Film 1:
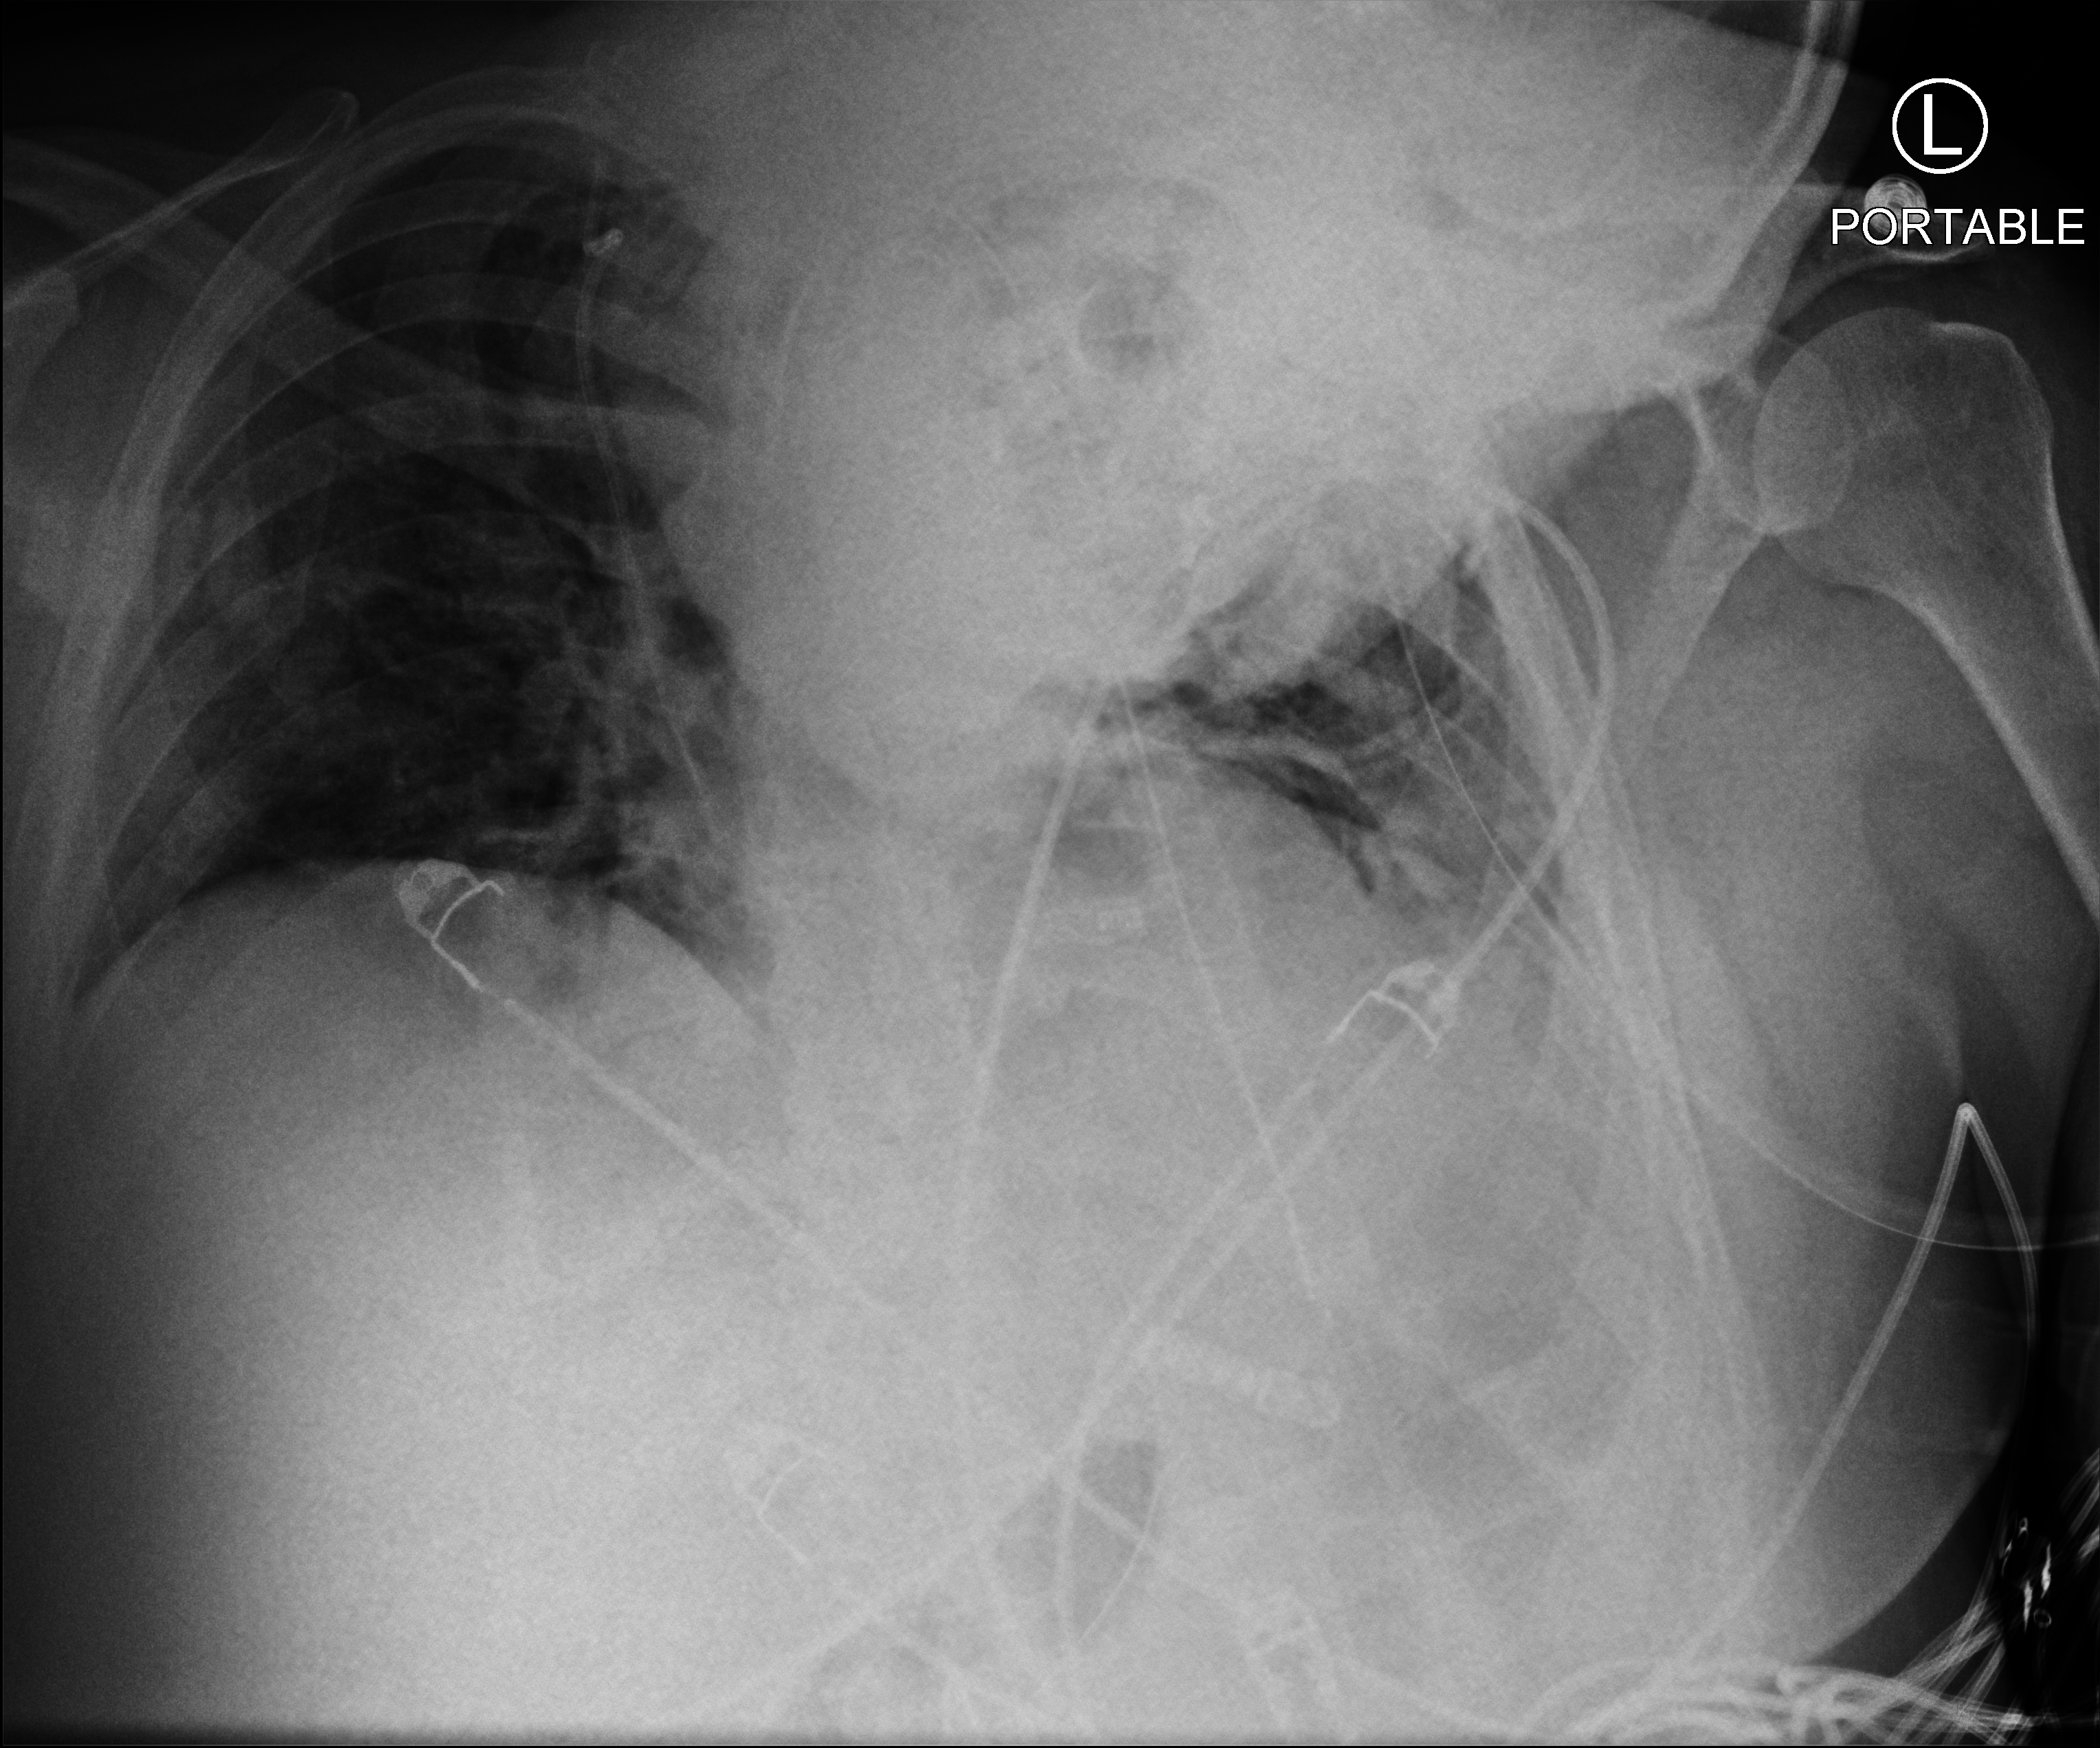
Chest X-ray, frontal view.
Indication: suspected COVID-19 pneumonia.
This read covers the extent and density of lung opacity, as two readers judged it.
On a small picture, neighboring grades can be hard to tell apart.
Right lung: clear to one reader; ground-glass opacity involving 25–50% to the other. Left lung: one reader saw ground-glass opacity, involving 25–50%; the other saw mixed opacity, mostly ground-glass, involving 25–50%.
Note: limited view of the left lung; left apex obscured.
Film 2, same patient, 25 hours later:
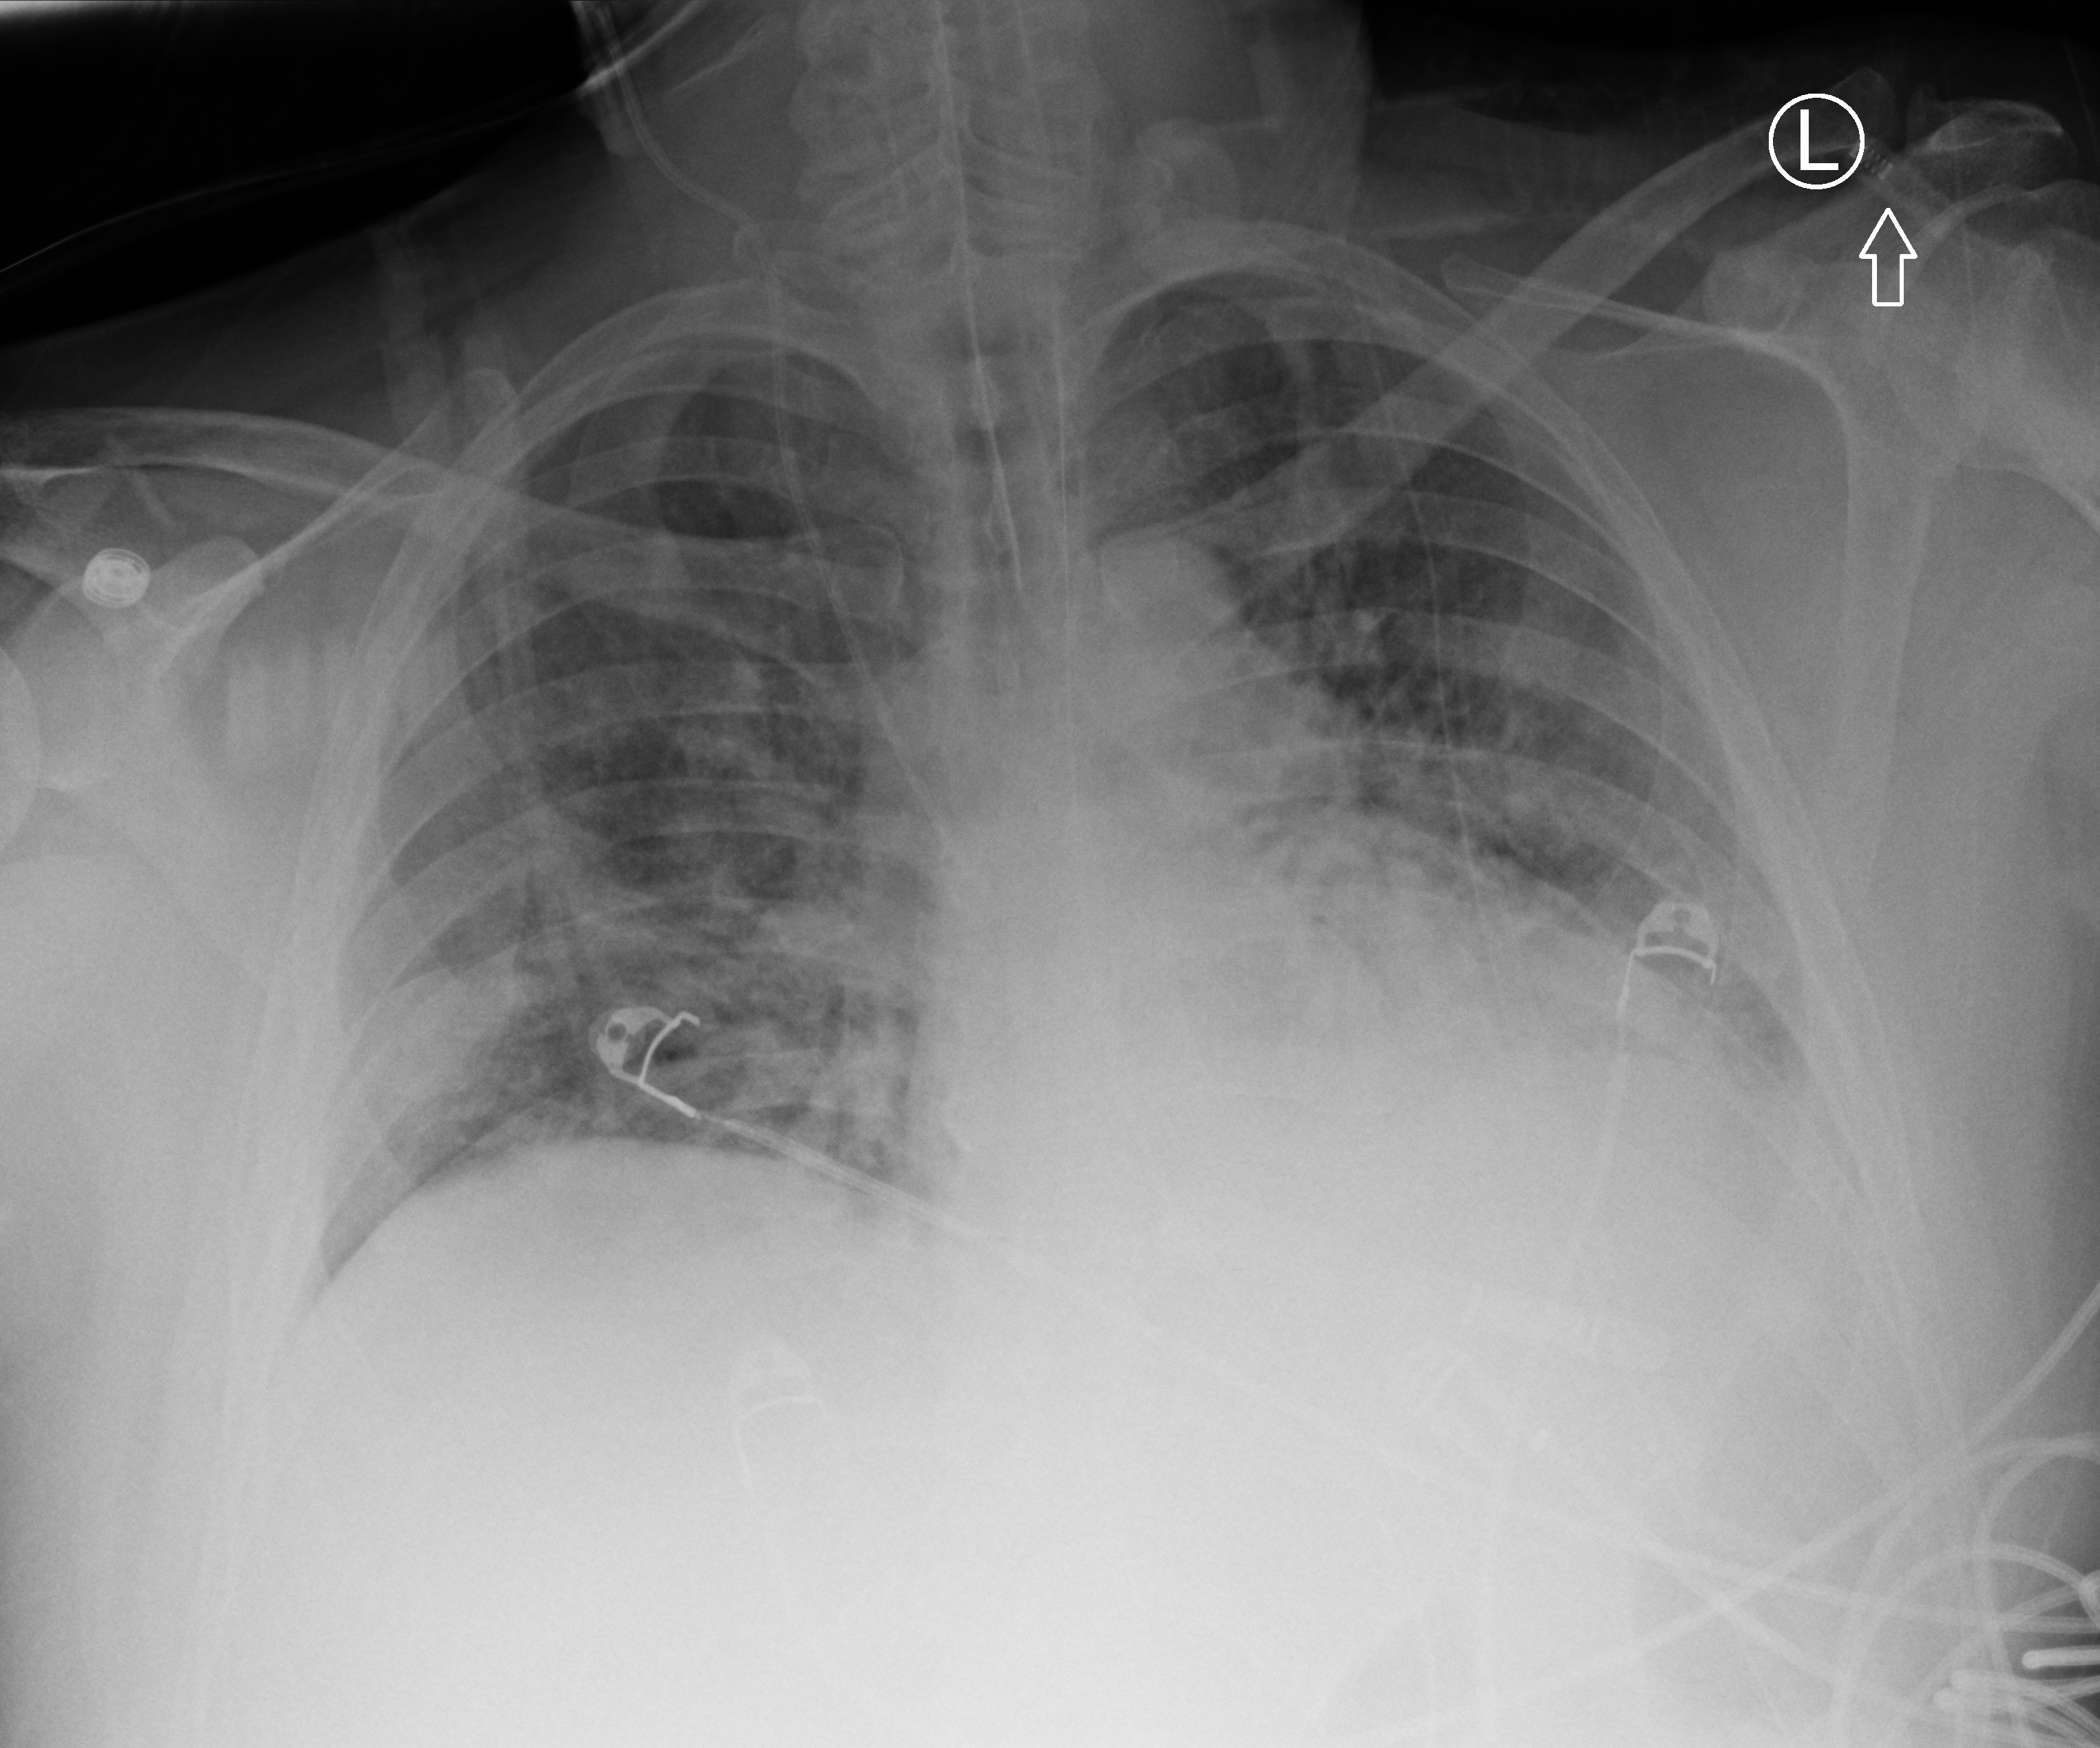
Right lung: one reader saw ground-glass opacity, involving 25–50%; the other saw mixed opacity, mostly ground-glass, involving 51–75%. Left lung: one reader saw ground-glass opacity, involving 25–50%; the other saw mixed opacity, mostly ground-glass, involving 51–75%.
Note: left apex obscured.
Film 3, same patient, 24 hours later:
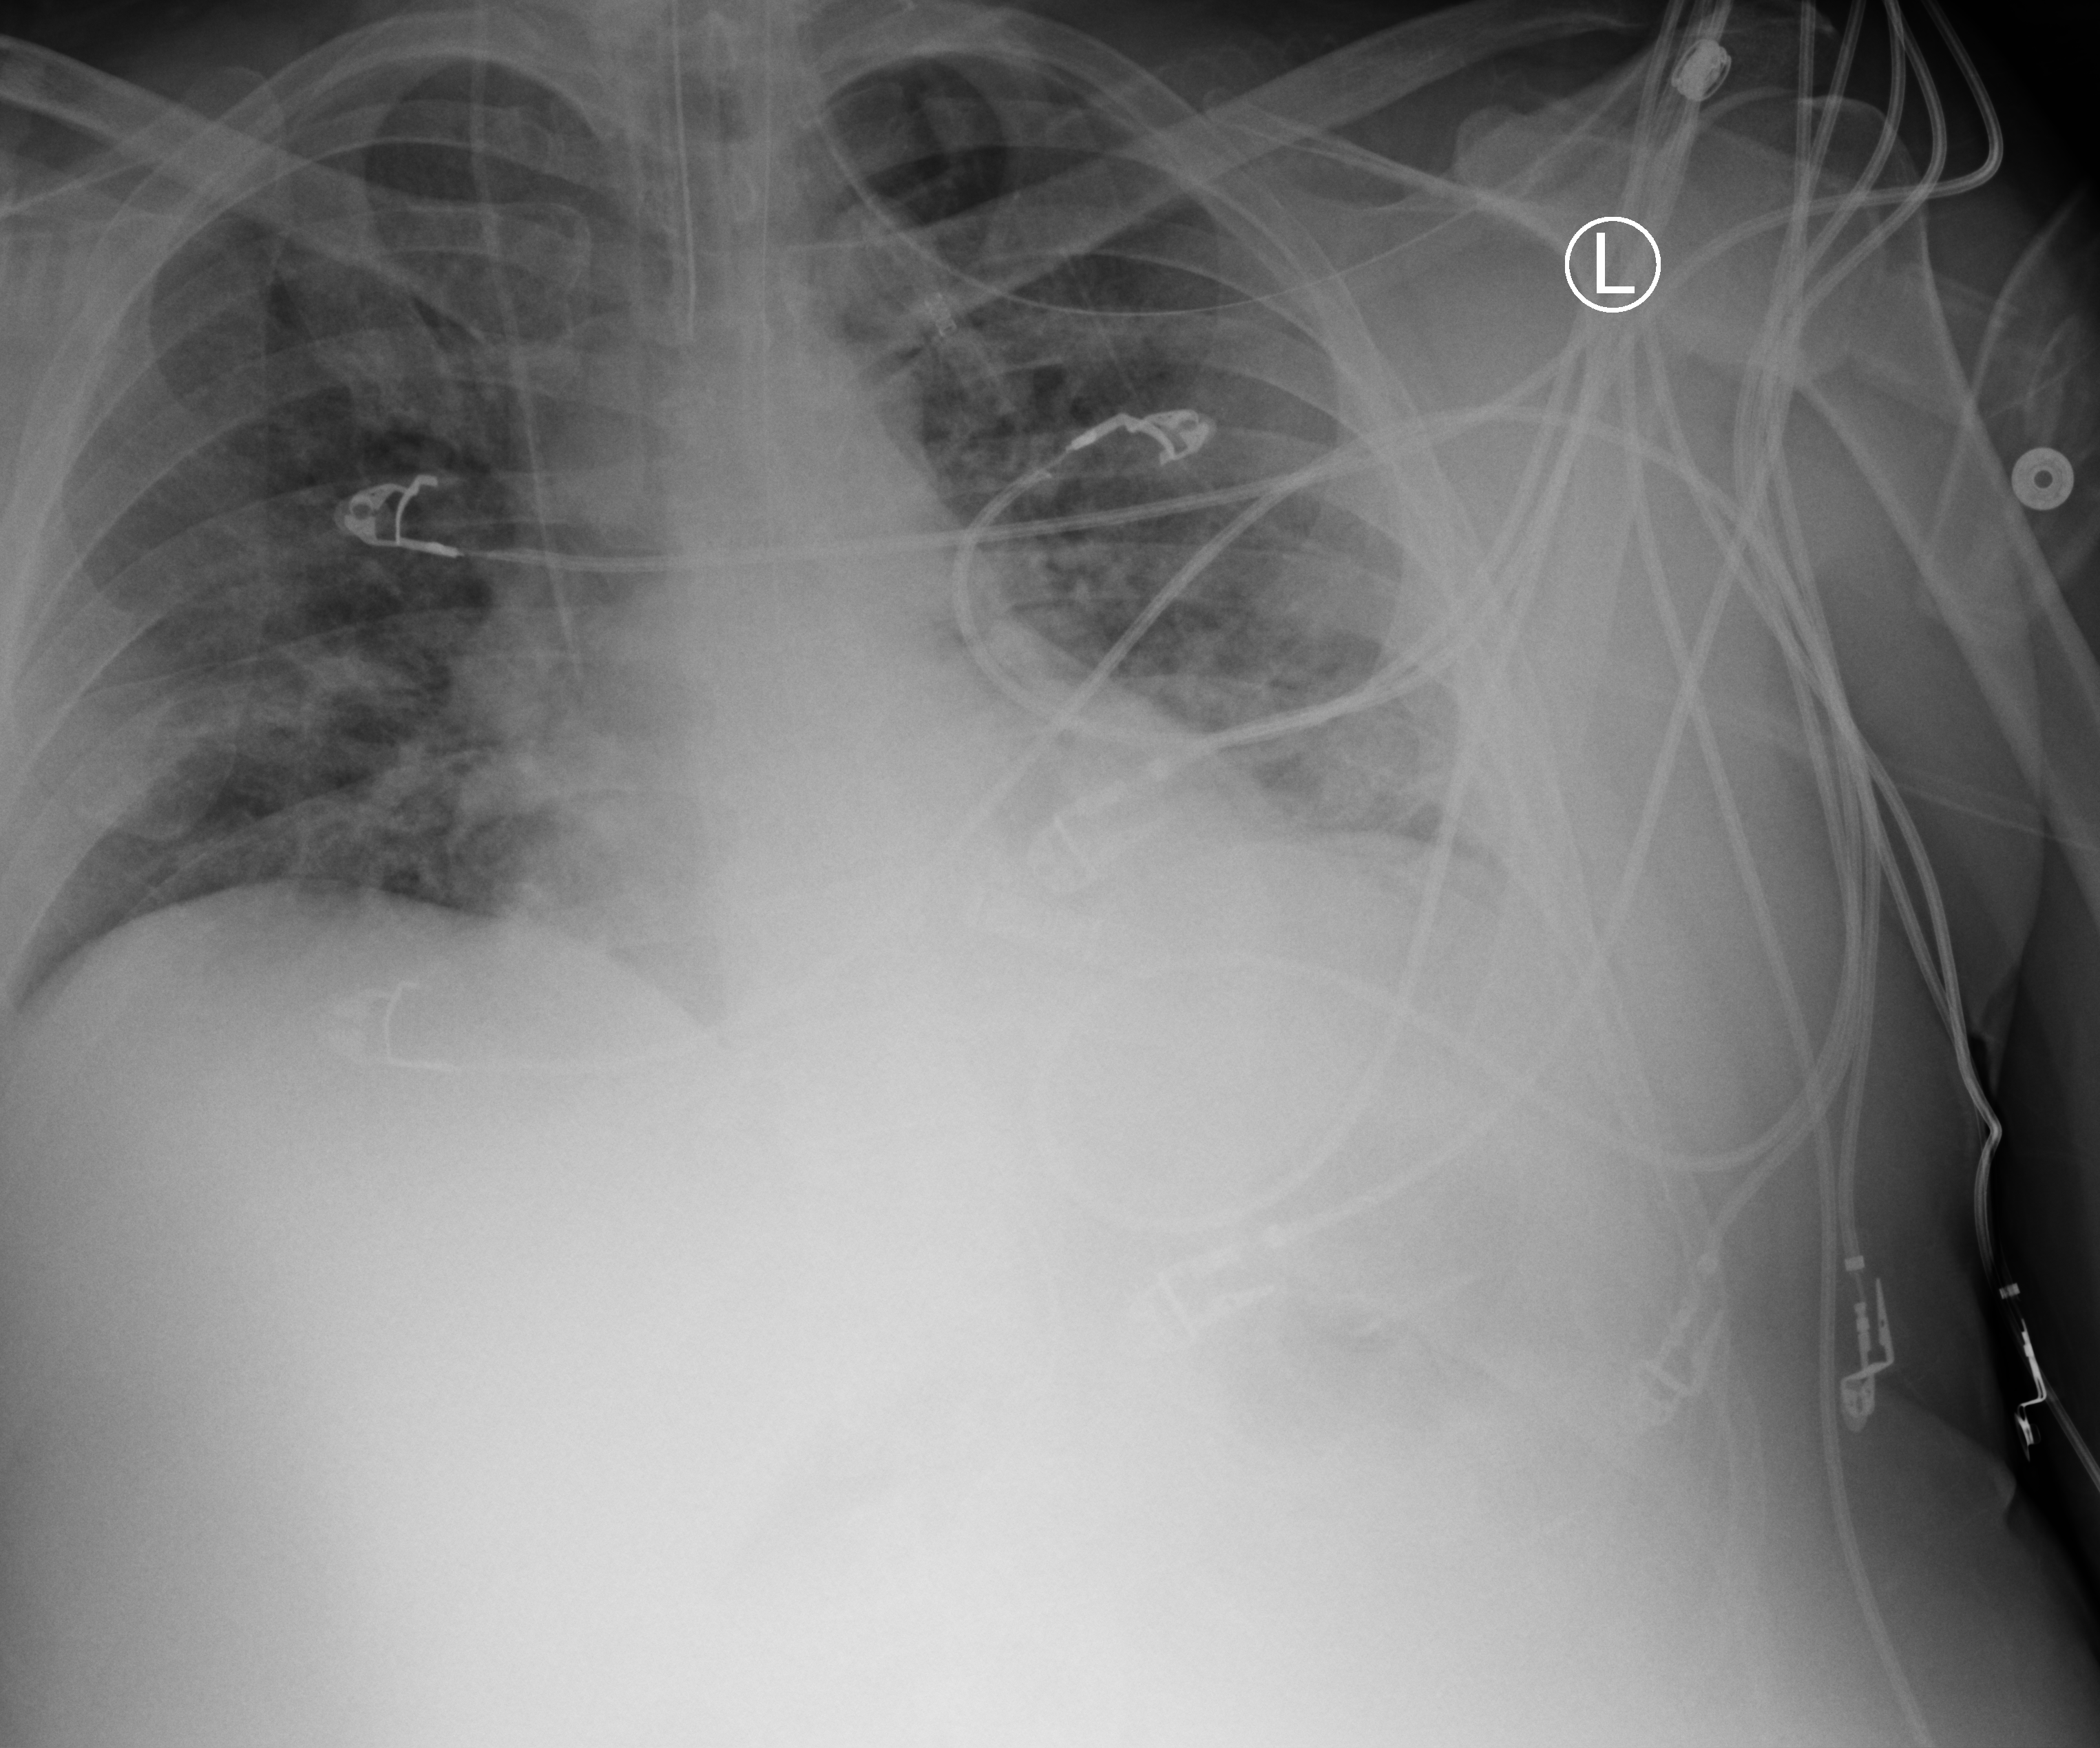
Right lung: ground-glass opacity, involving 25–50%. Left lung: ground-glass opacity, involving 25–75% (readers differ).
From the first film to the last, mean total extent rose from 3 to 4.5 of 8.